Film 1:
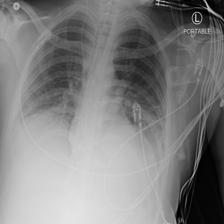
Frontal chest film.
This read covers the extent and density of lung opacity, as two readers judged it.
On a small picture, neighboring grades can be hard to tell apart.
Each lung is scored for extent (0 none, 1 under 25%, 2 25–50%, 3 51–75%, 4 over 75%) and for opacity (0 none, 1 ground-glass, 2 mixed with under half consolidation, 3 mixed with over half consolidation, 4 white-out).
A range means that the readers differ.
Right lung extent 1, opacity 1; left lung extent 1–2, opacity 1. Mean totals: extent 2.5 of 8, opacity 2 of 8.
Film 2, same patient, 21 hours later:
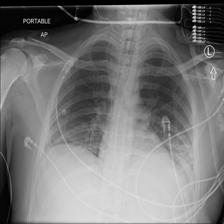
Right lung extent 1, opacity 1; left lung extent 1–2, opacity 1–2. Mean totals: extent 2.5 of 8, opacity 2.5 of 8.
The first and last films have the same mean total extent, 2.5 of 8.